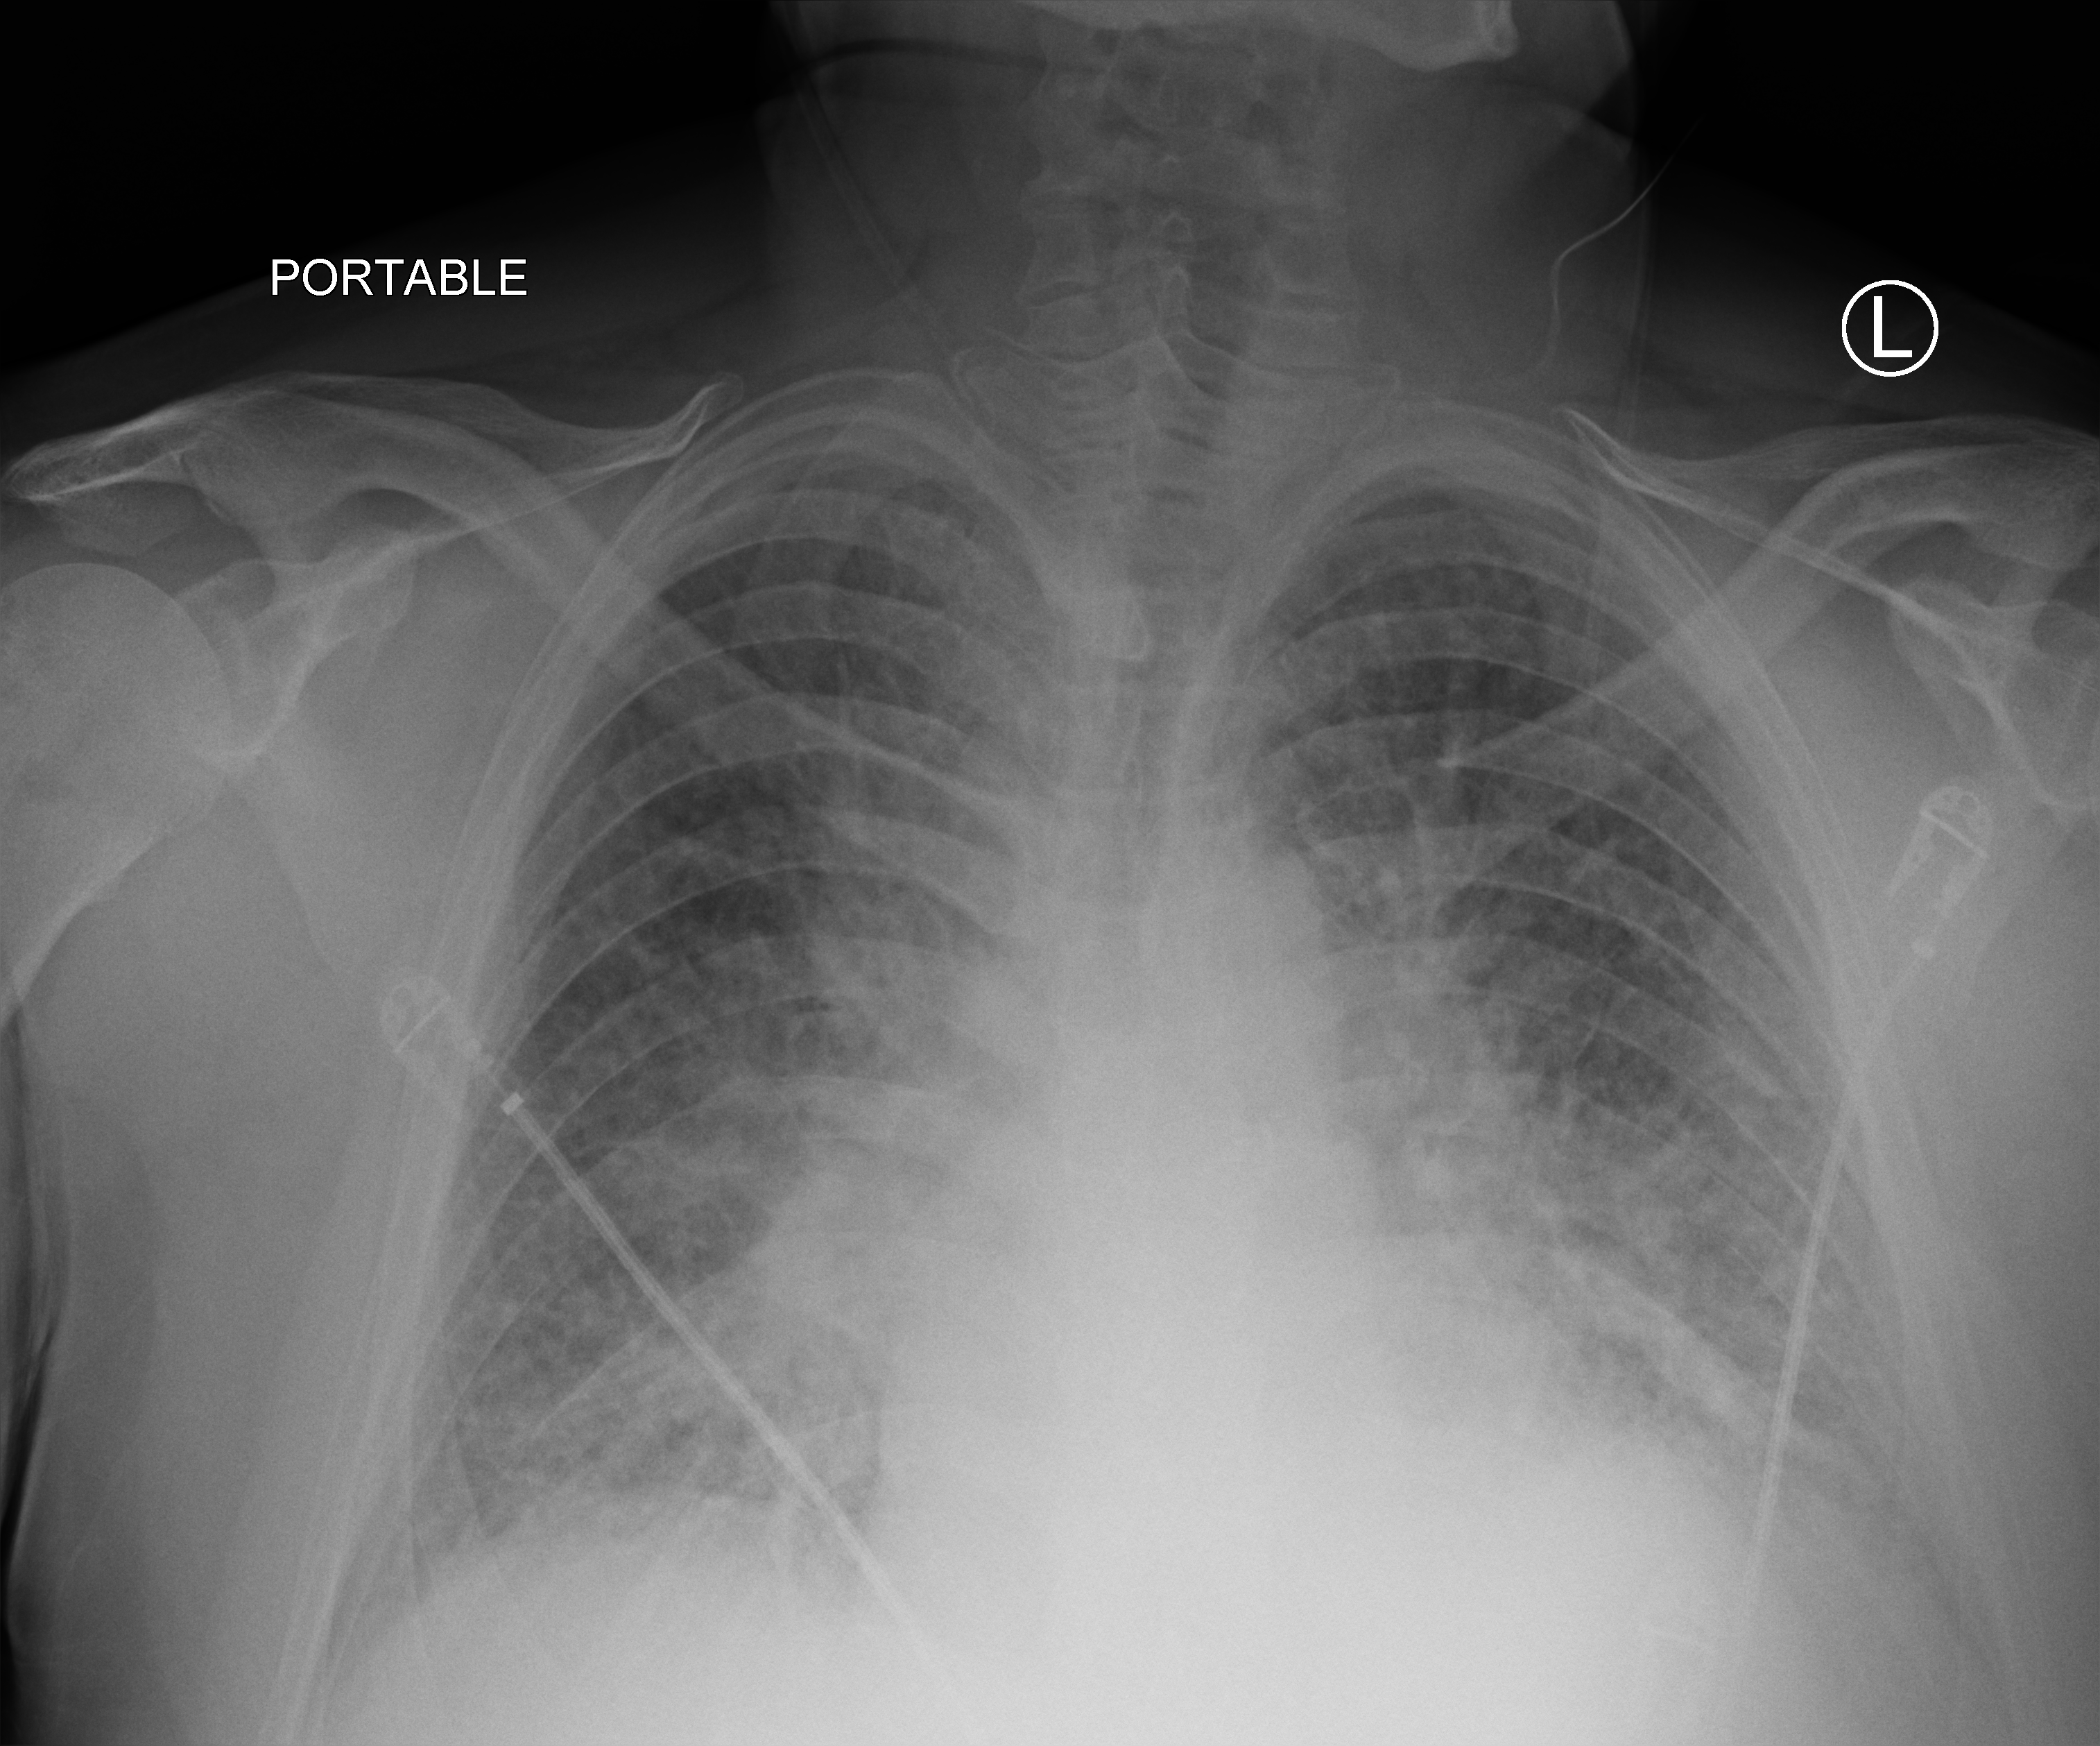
Frontal chest radiograph.
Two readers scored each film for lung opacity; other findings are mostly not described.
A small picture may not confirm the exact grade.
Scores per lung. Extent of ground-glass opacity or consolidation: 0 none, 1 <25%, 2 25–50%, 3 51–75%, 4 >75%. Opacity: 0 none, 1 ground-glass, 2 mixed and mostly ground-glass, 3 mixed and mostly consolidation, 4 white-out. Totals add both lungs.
Reader 1: extent right 4, left 4 (total 8); opacity right 2, left 2 (total 4).
Reader 2: extent right 4, left 4 (total 8); opacity right 2, left 2 (total 4).
Note: small left pleural effusion.